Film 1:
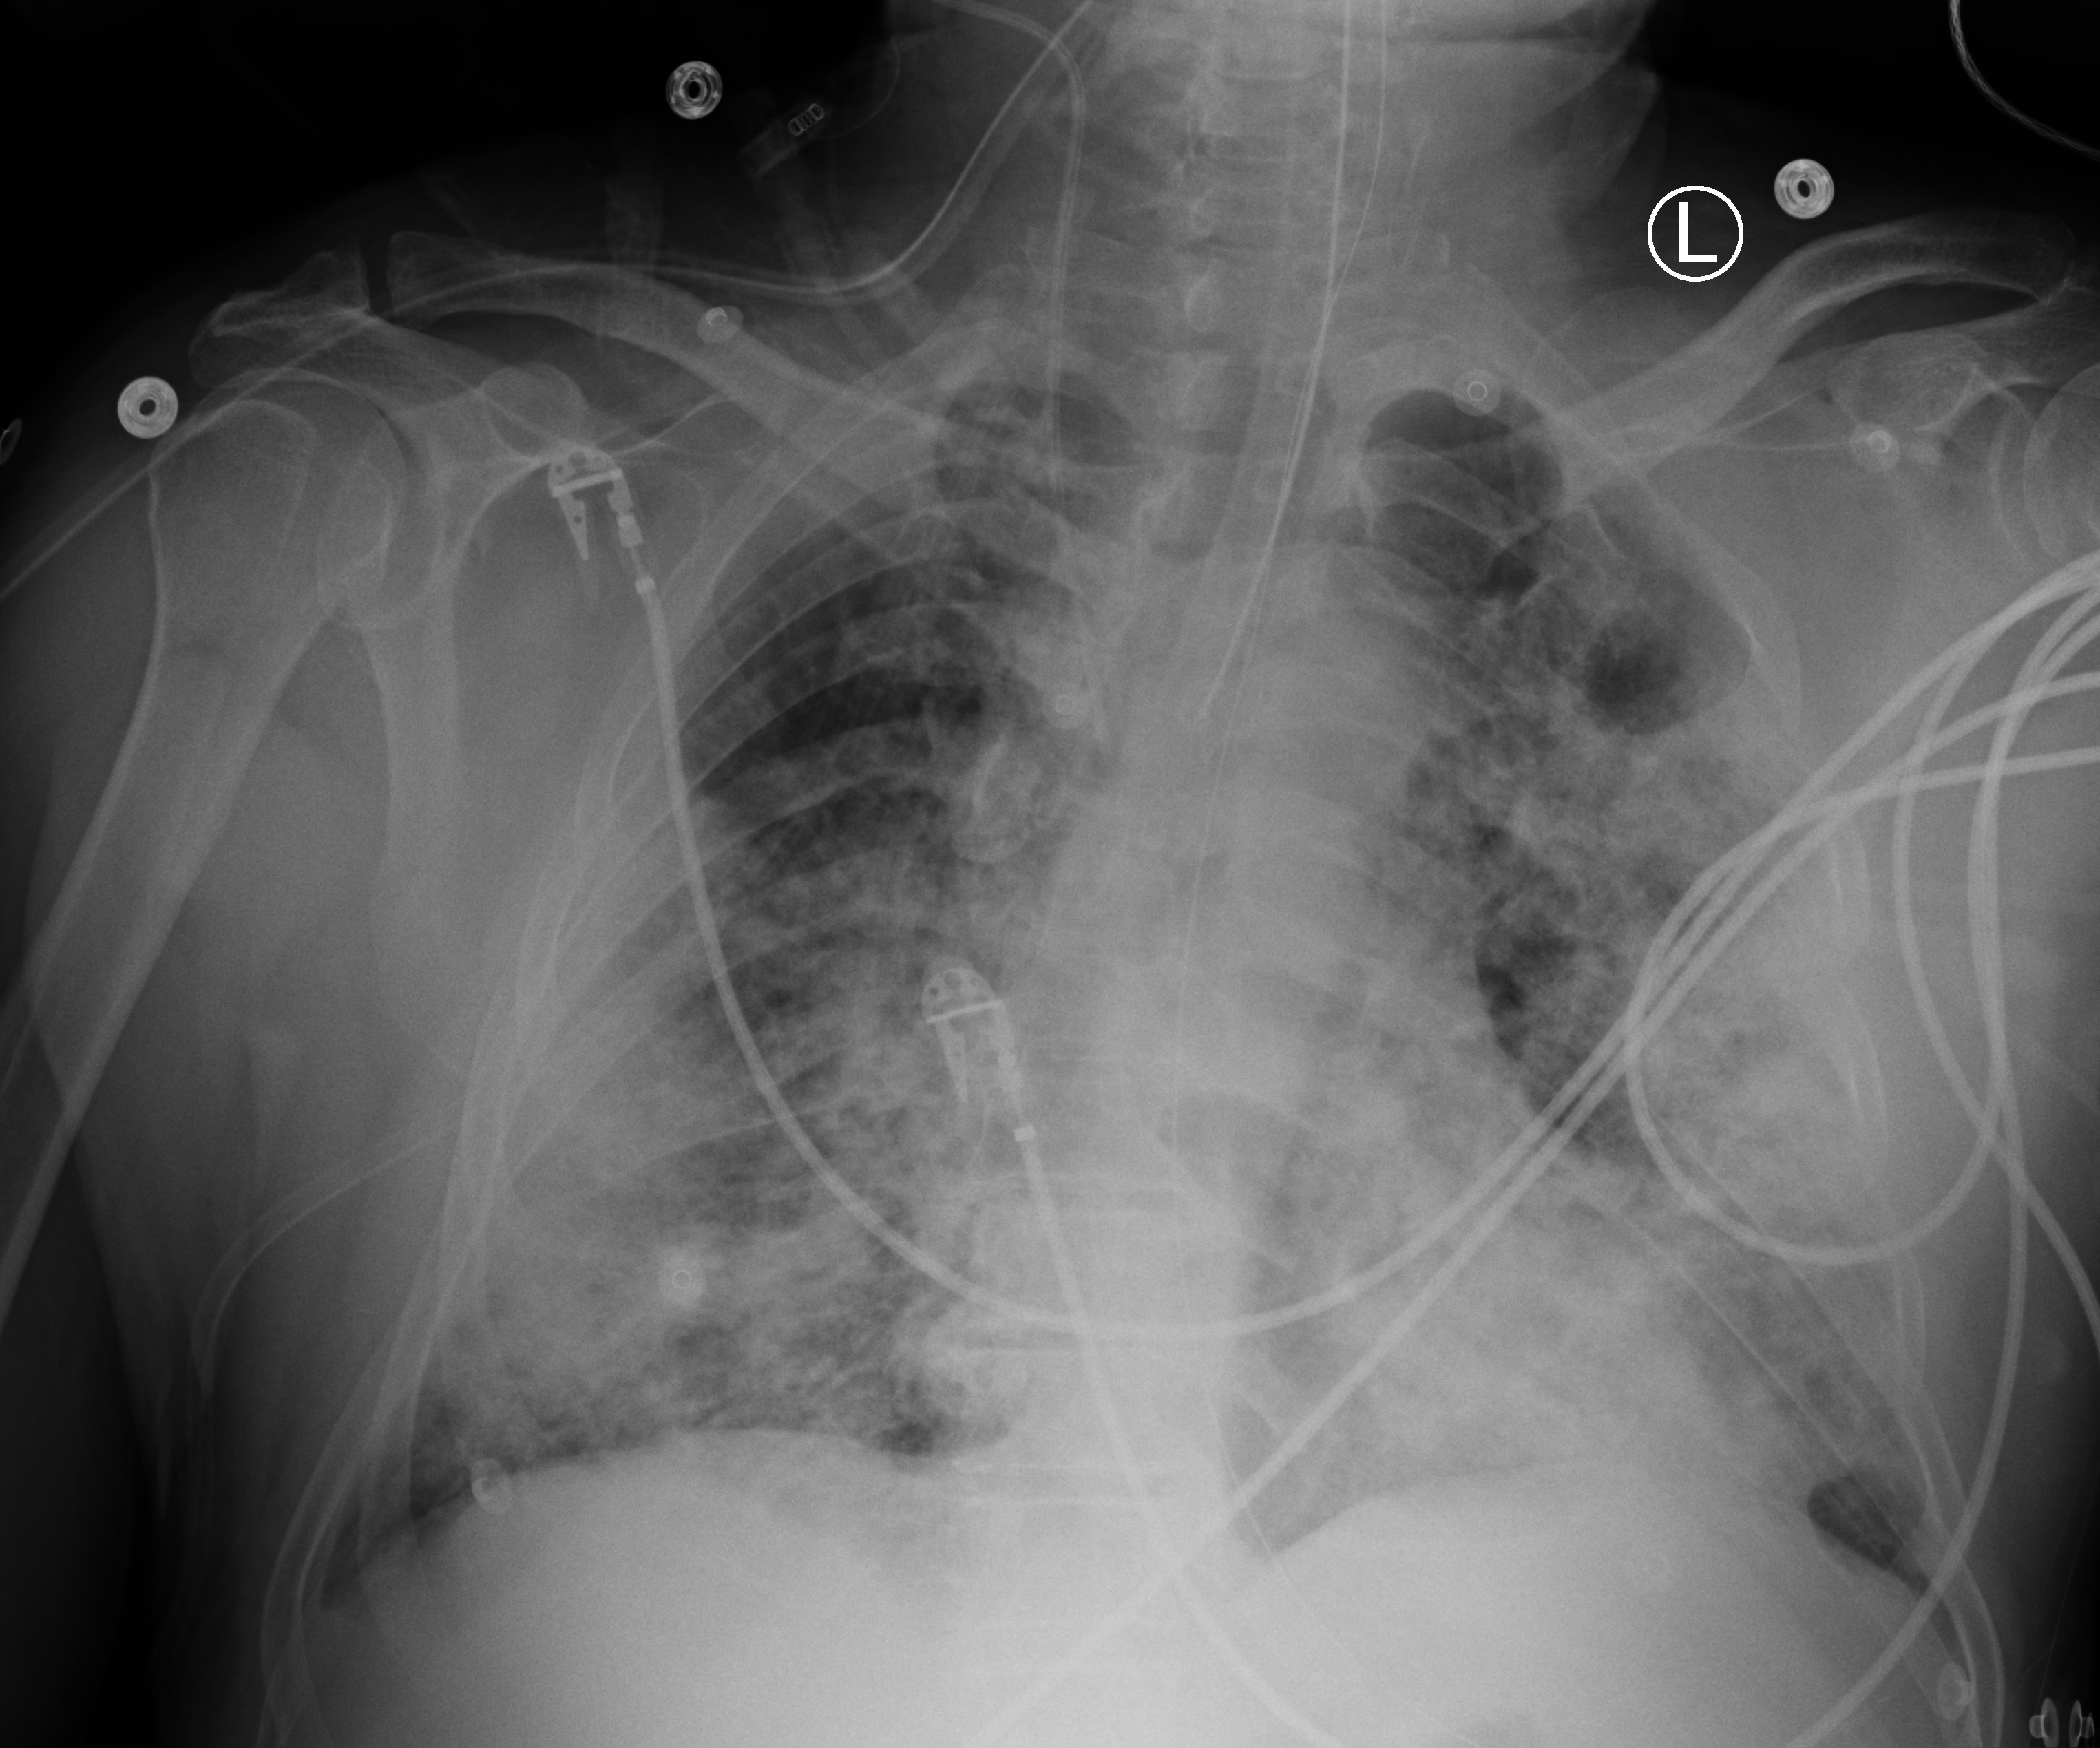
Chest X-ray, frontal view.
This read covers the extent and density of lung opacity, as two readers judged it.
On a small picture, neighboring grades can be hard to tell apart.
Right lung: mixed opacity, mostly consolidation, involving 51–75%. Left lung: mixed opacity, mostly consolidation, involving over 75%.
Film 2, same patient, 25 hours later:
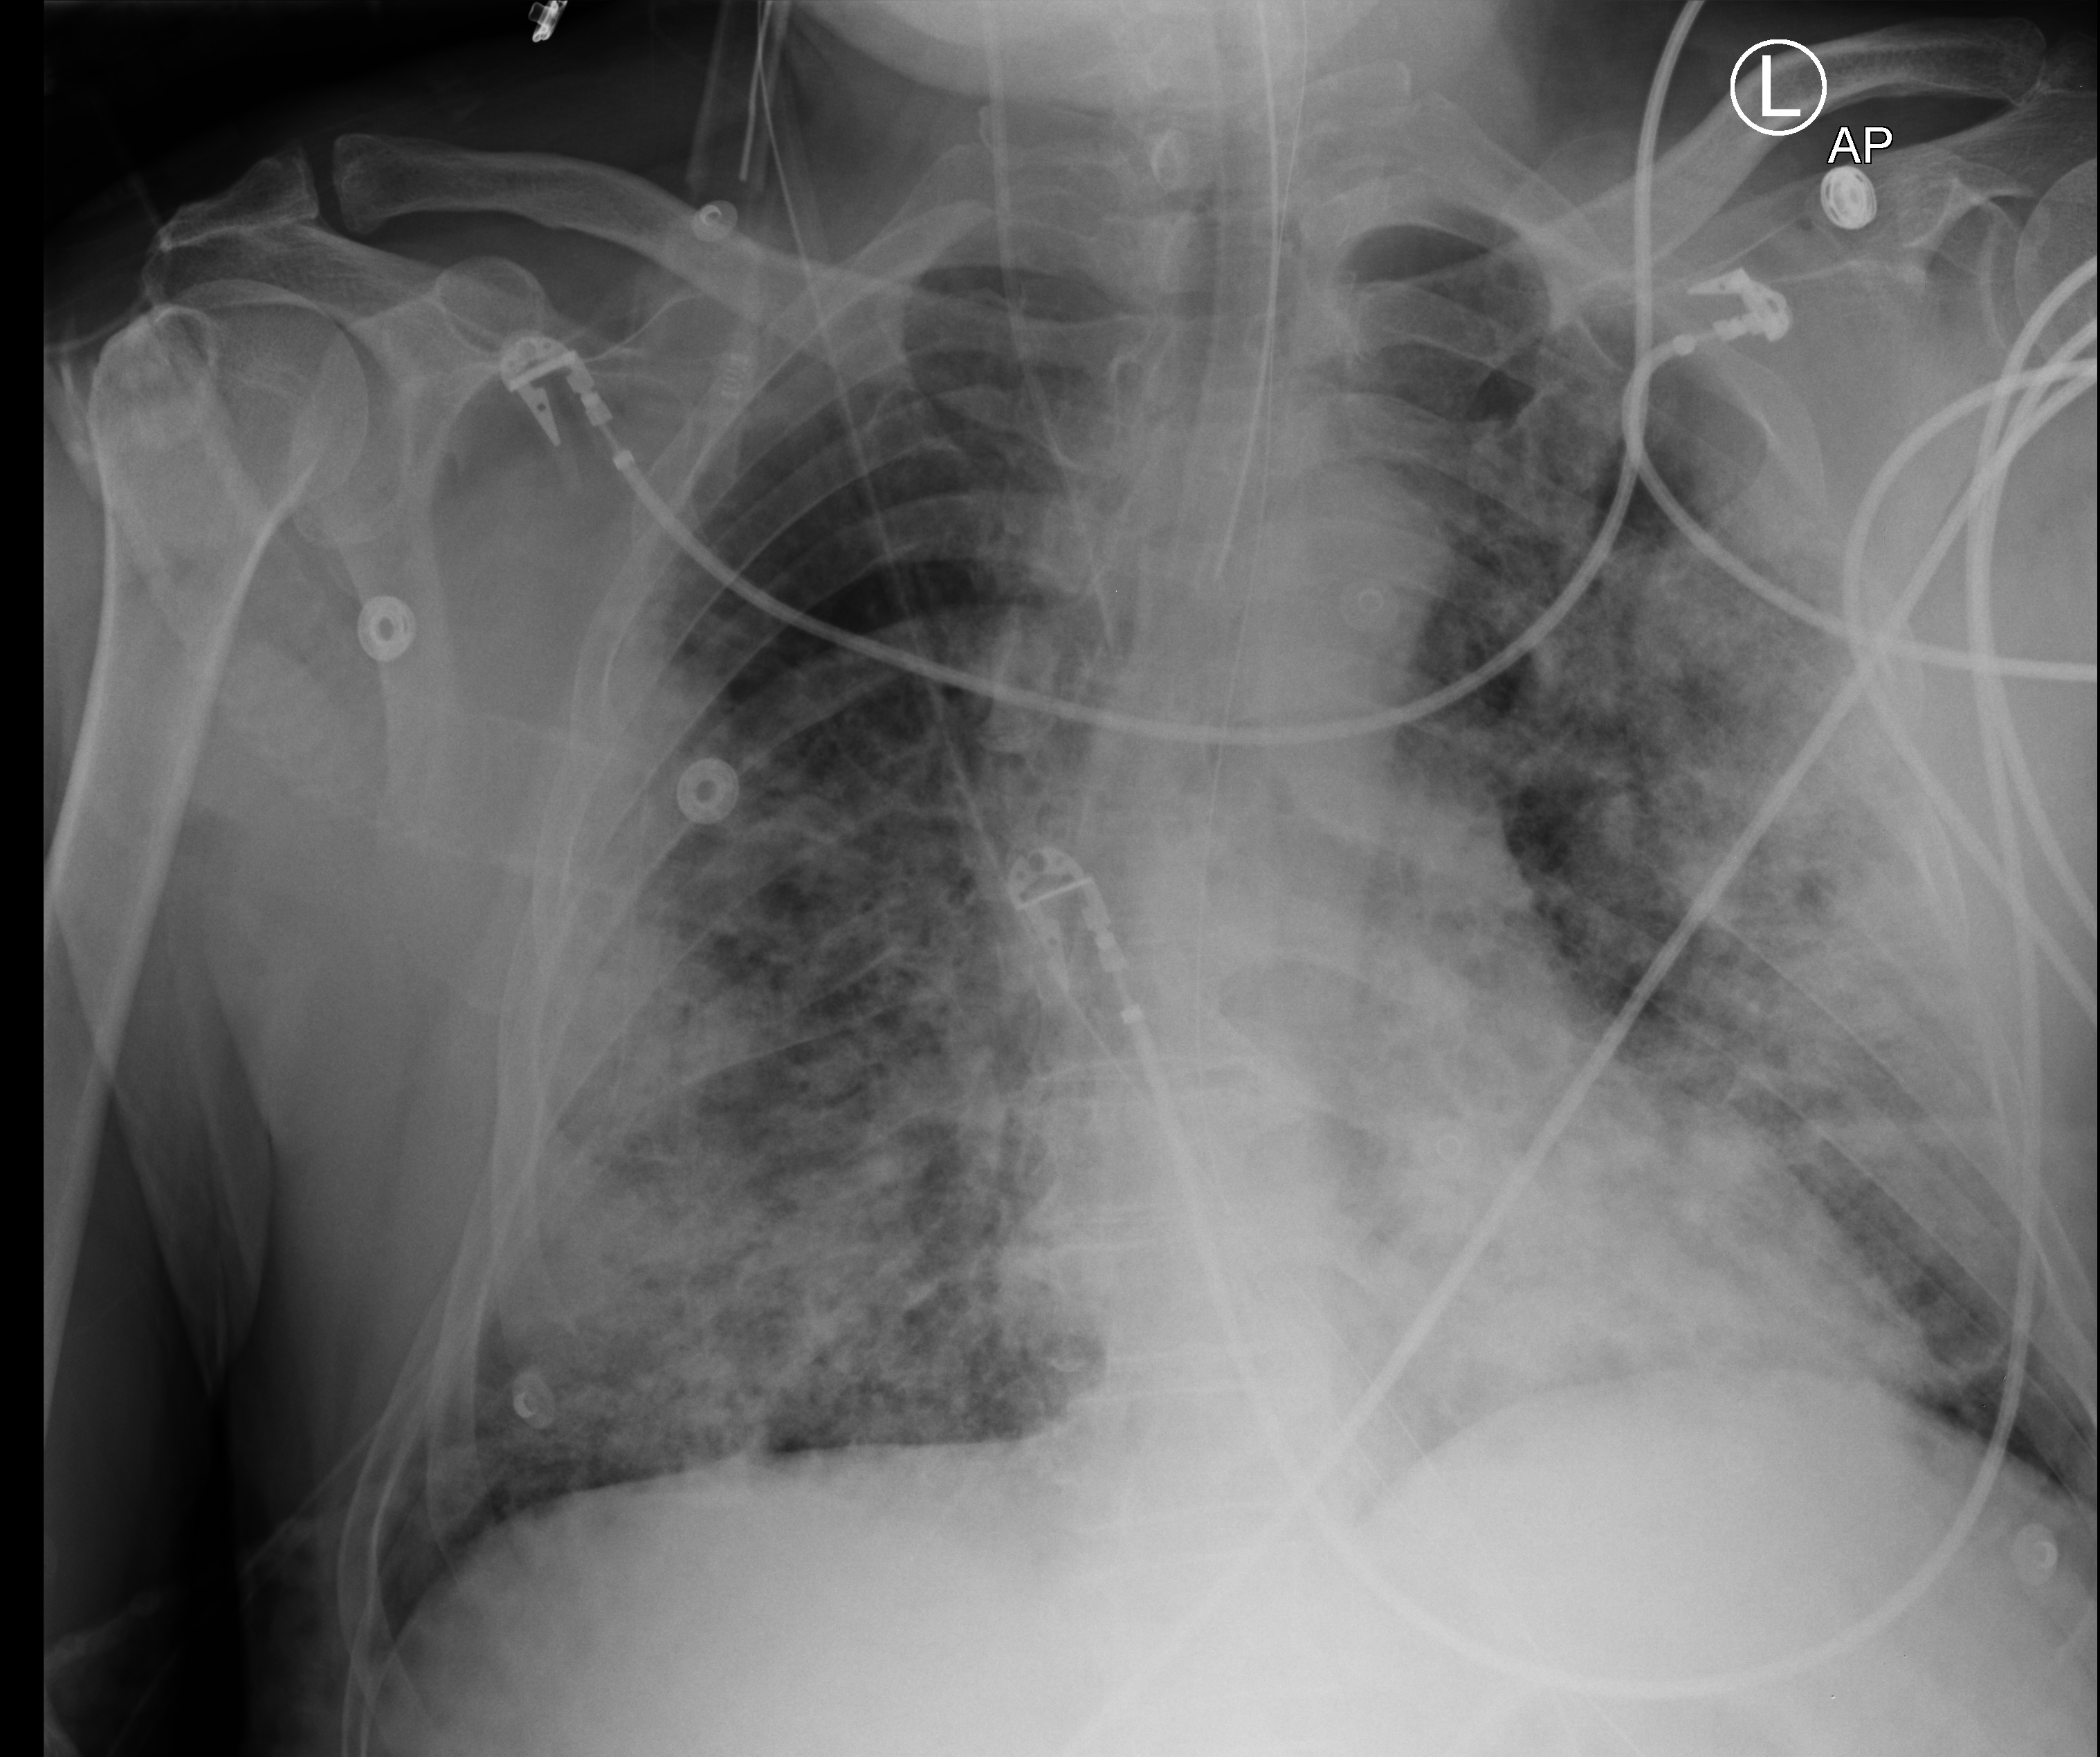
Right lung: mixed opacity, mostly consolidation, involving 51–75%. Left lung: mixed opacity, mostly consolidation, involving over 75%.
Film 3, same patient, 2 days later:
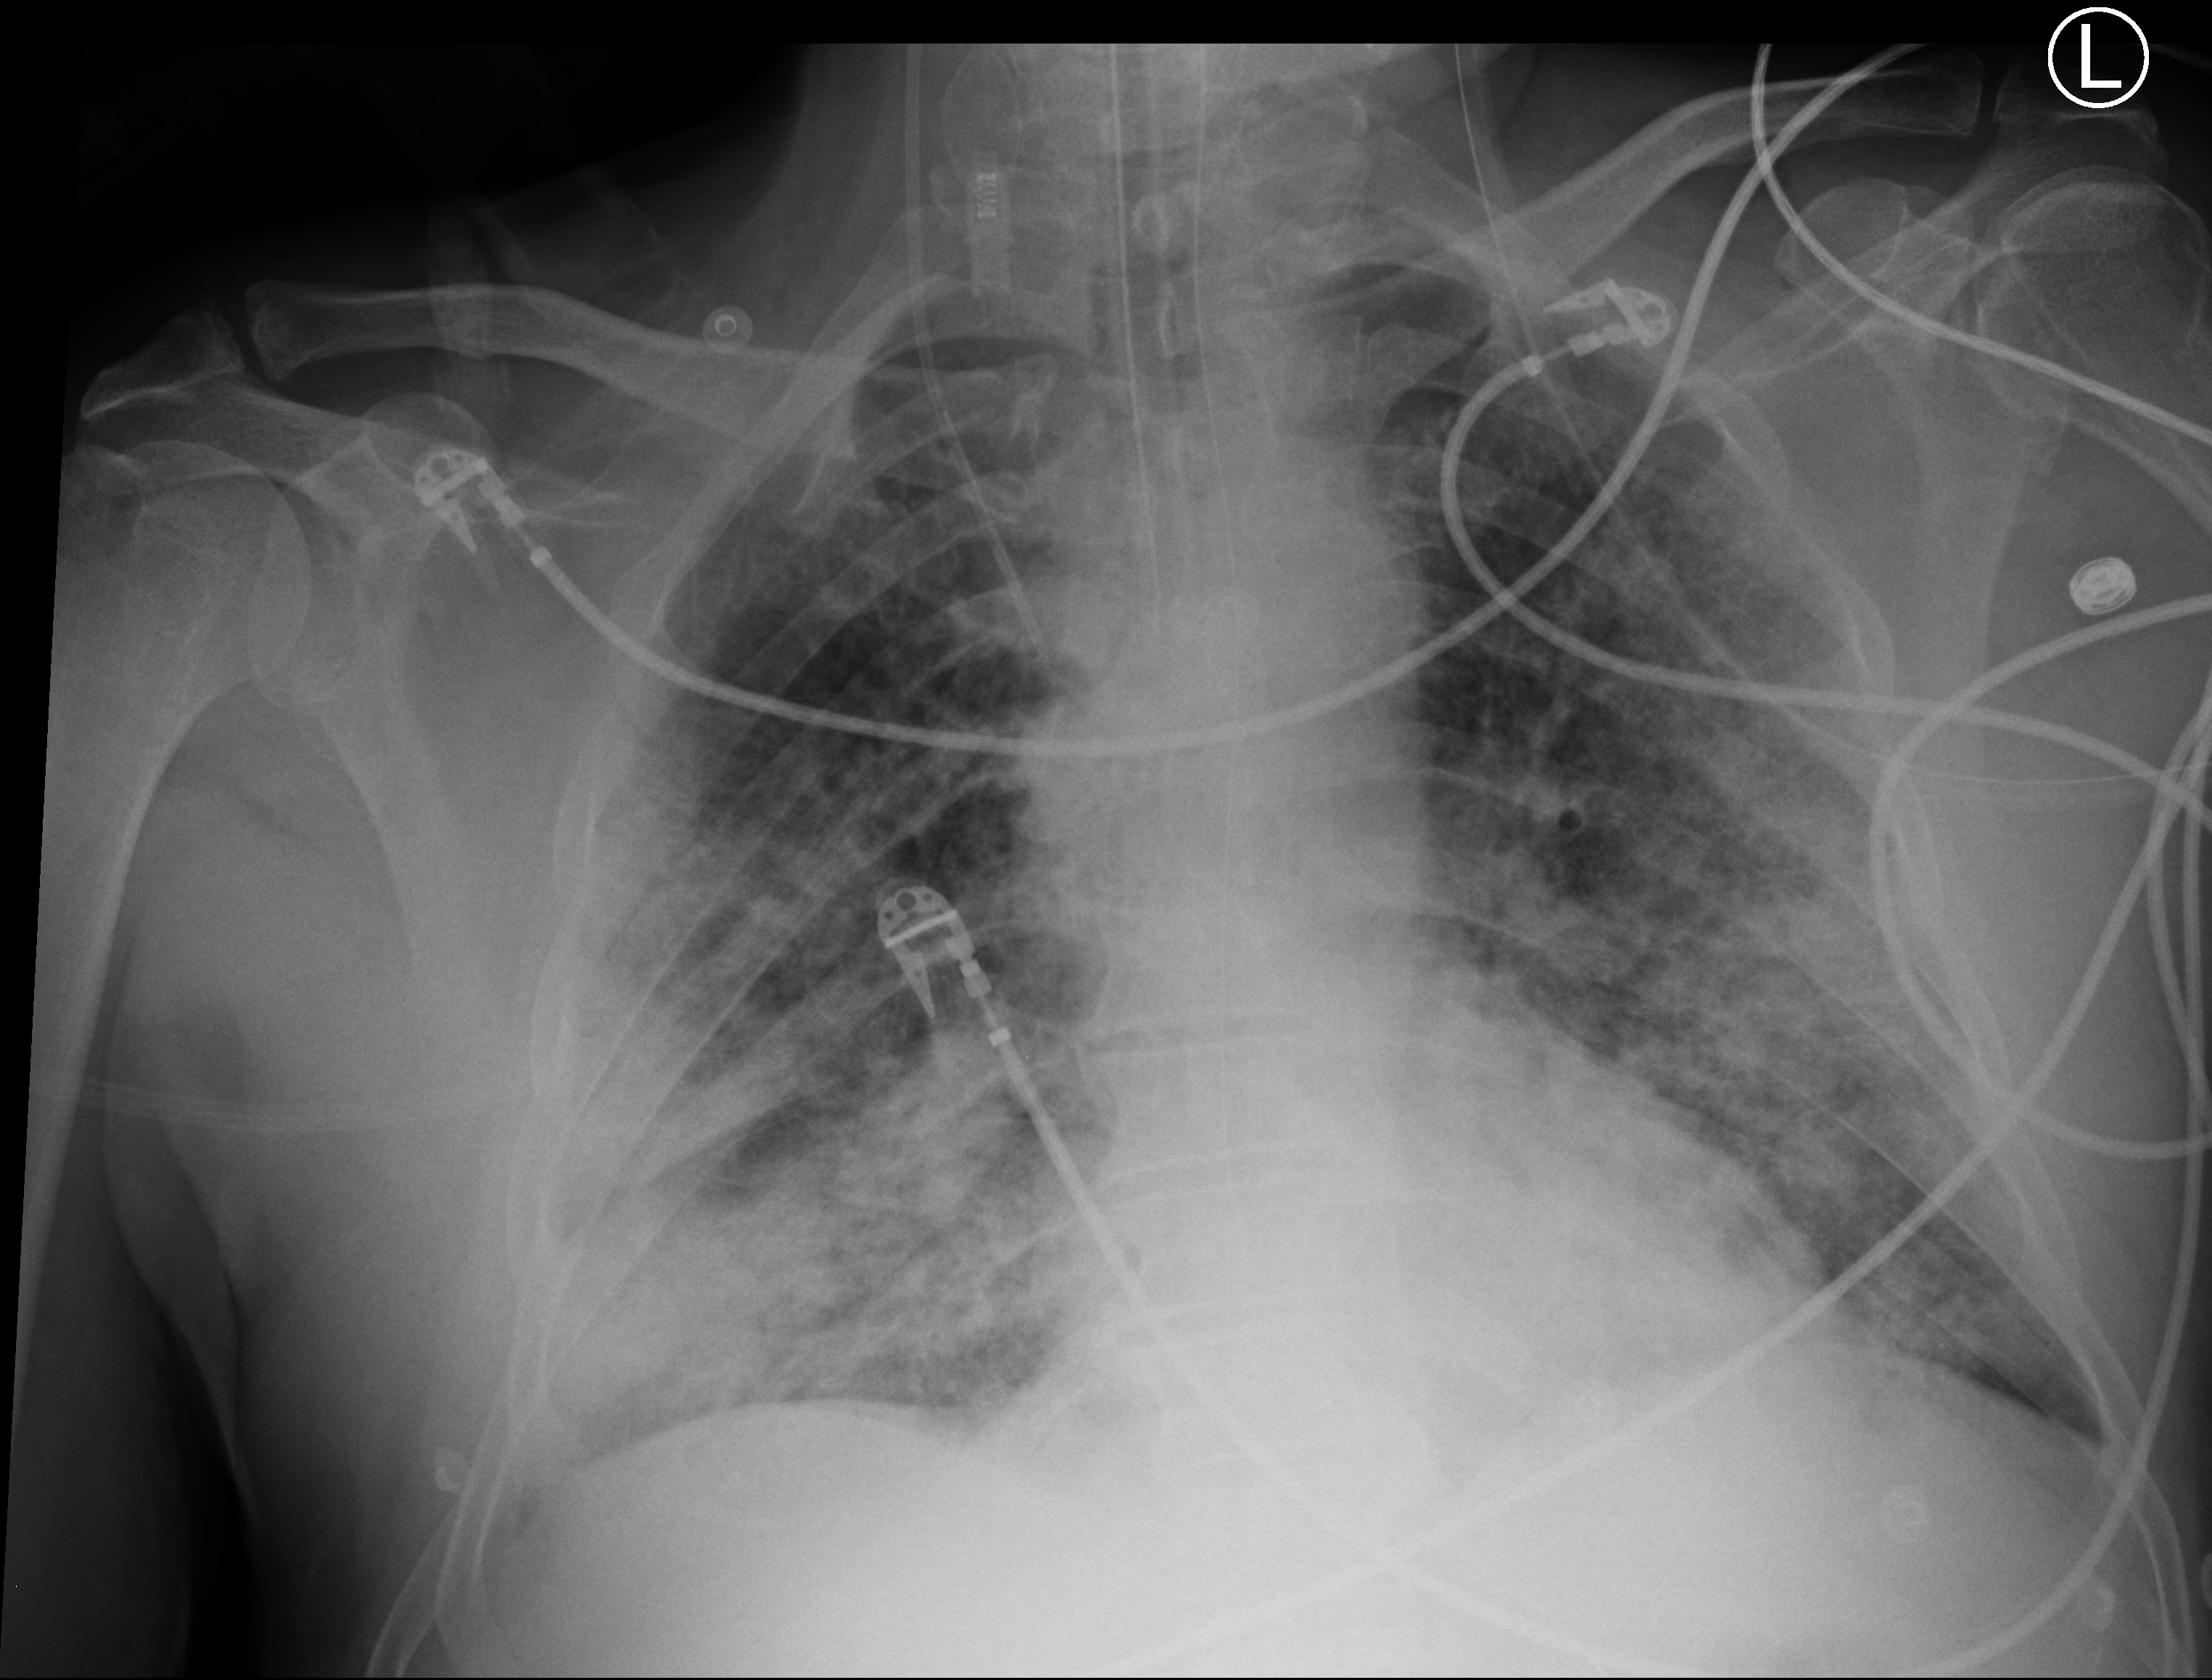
Right lung: mixed opacity, mostly consolidation, involving 51–75%. Left lung: one reader saw mixed opacity, mostly consolidation, involving over 75%; the other saw mixed opacity, mostly ground-glass, involving over 75%.
The first and last films have the same mean total extent, 7 of 8.